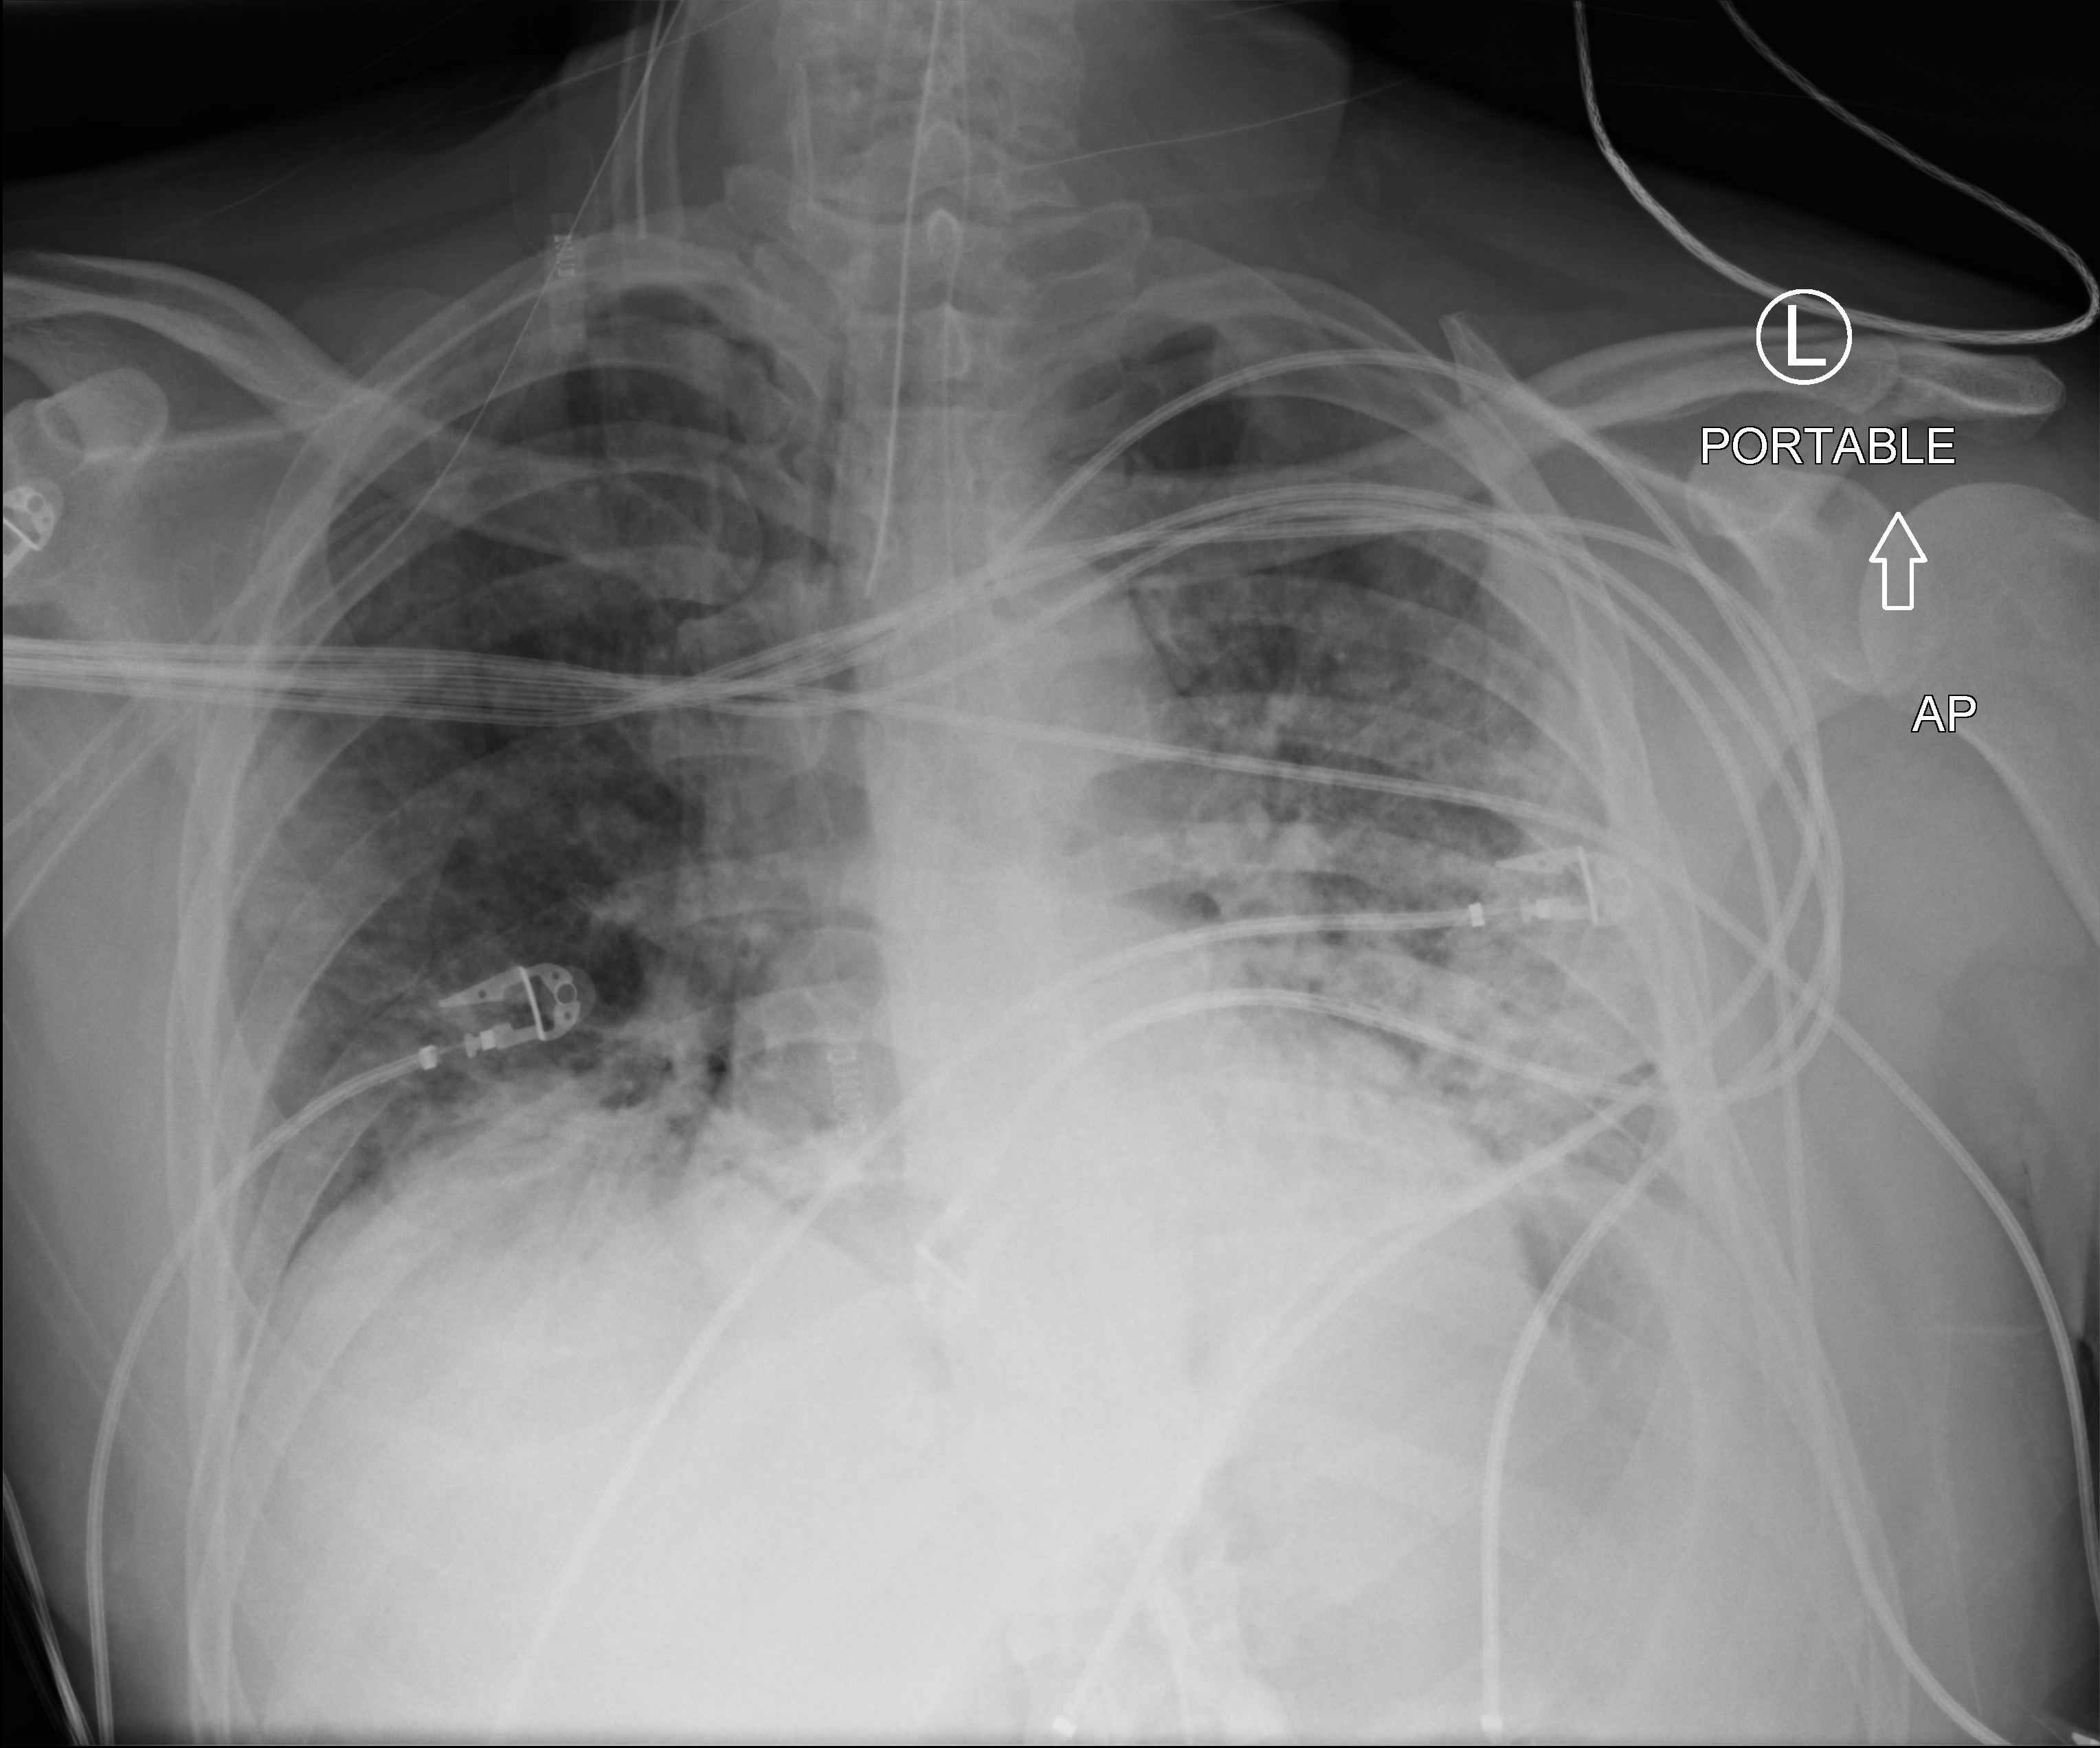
Frontal chest radiograph.
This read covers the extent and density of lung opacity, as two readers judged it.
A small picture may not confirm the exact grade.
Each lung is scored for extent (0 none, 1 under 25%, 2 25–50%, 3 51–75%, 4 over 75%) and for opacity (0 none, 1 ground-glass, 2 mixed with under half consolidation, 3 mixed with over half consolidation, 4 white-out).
Reader 1: extent right 1, left 3 (total 4); opacity right 2, left 2 (total 4).
Reader 2: extent right 2, left 4 (total 6); opacity right 2, left 3 (total 5).